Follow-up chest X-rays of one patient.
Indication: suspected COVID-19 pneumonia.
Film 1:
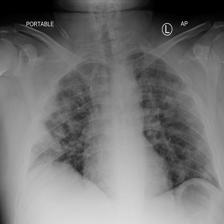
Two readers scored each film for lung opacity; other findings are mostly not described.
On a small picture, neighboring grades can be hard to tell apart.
Right lung: mixed opacity, mostly ground-glass, involving 51–100% (readers differ). Left lung: one reader saw mixed opacity, mostly ground-glass, involving 51–75%; the other saw ground-glass opacity, involving over 75%.
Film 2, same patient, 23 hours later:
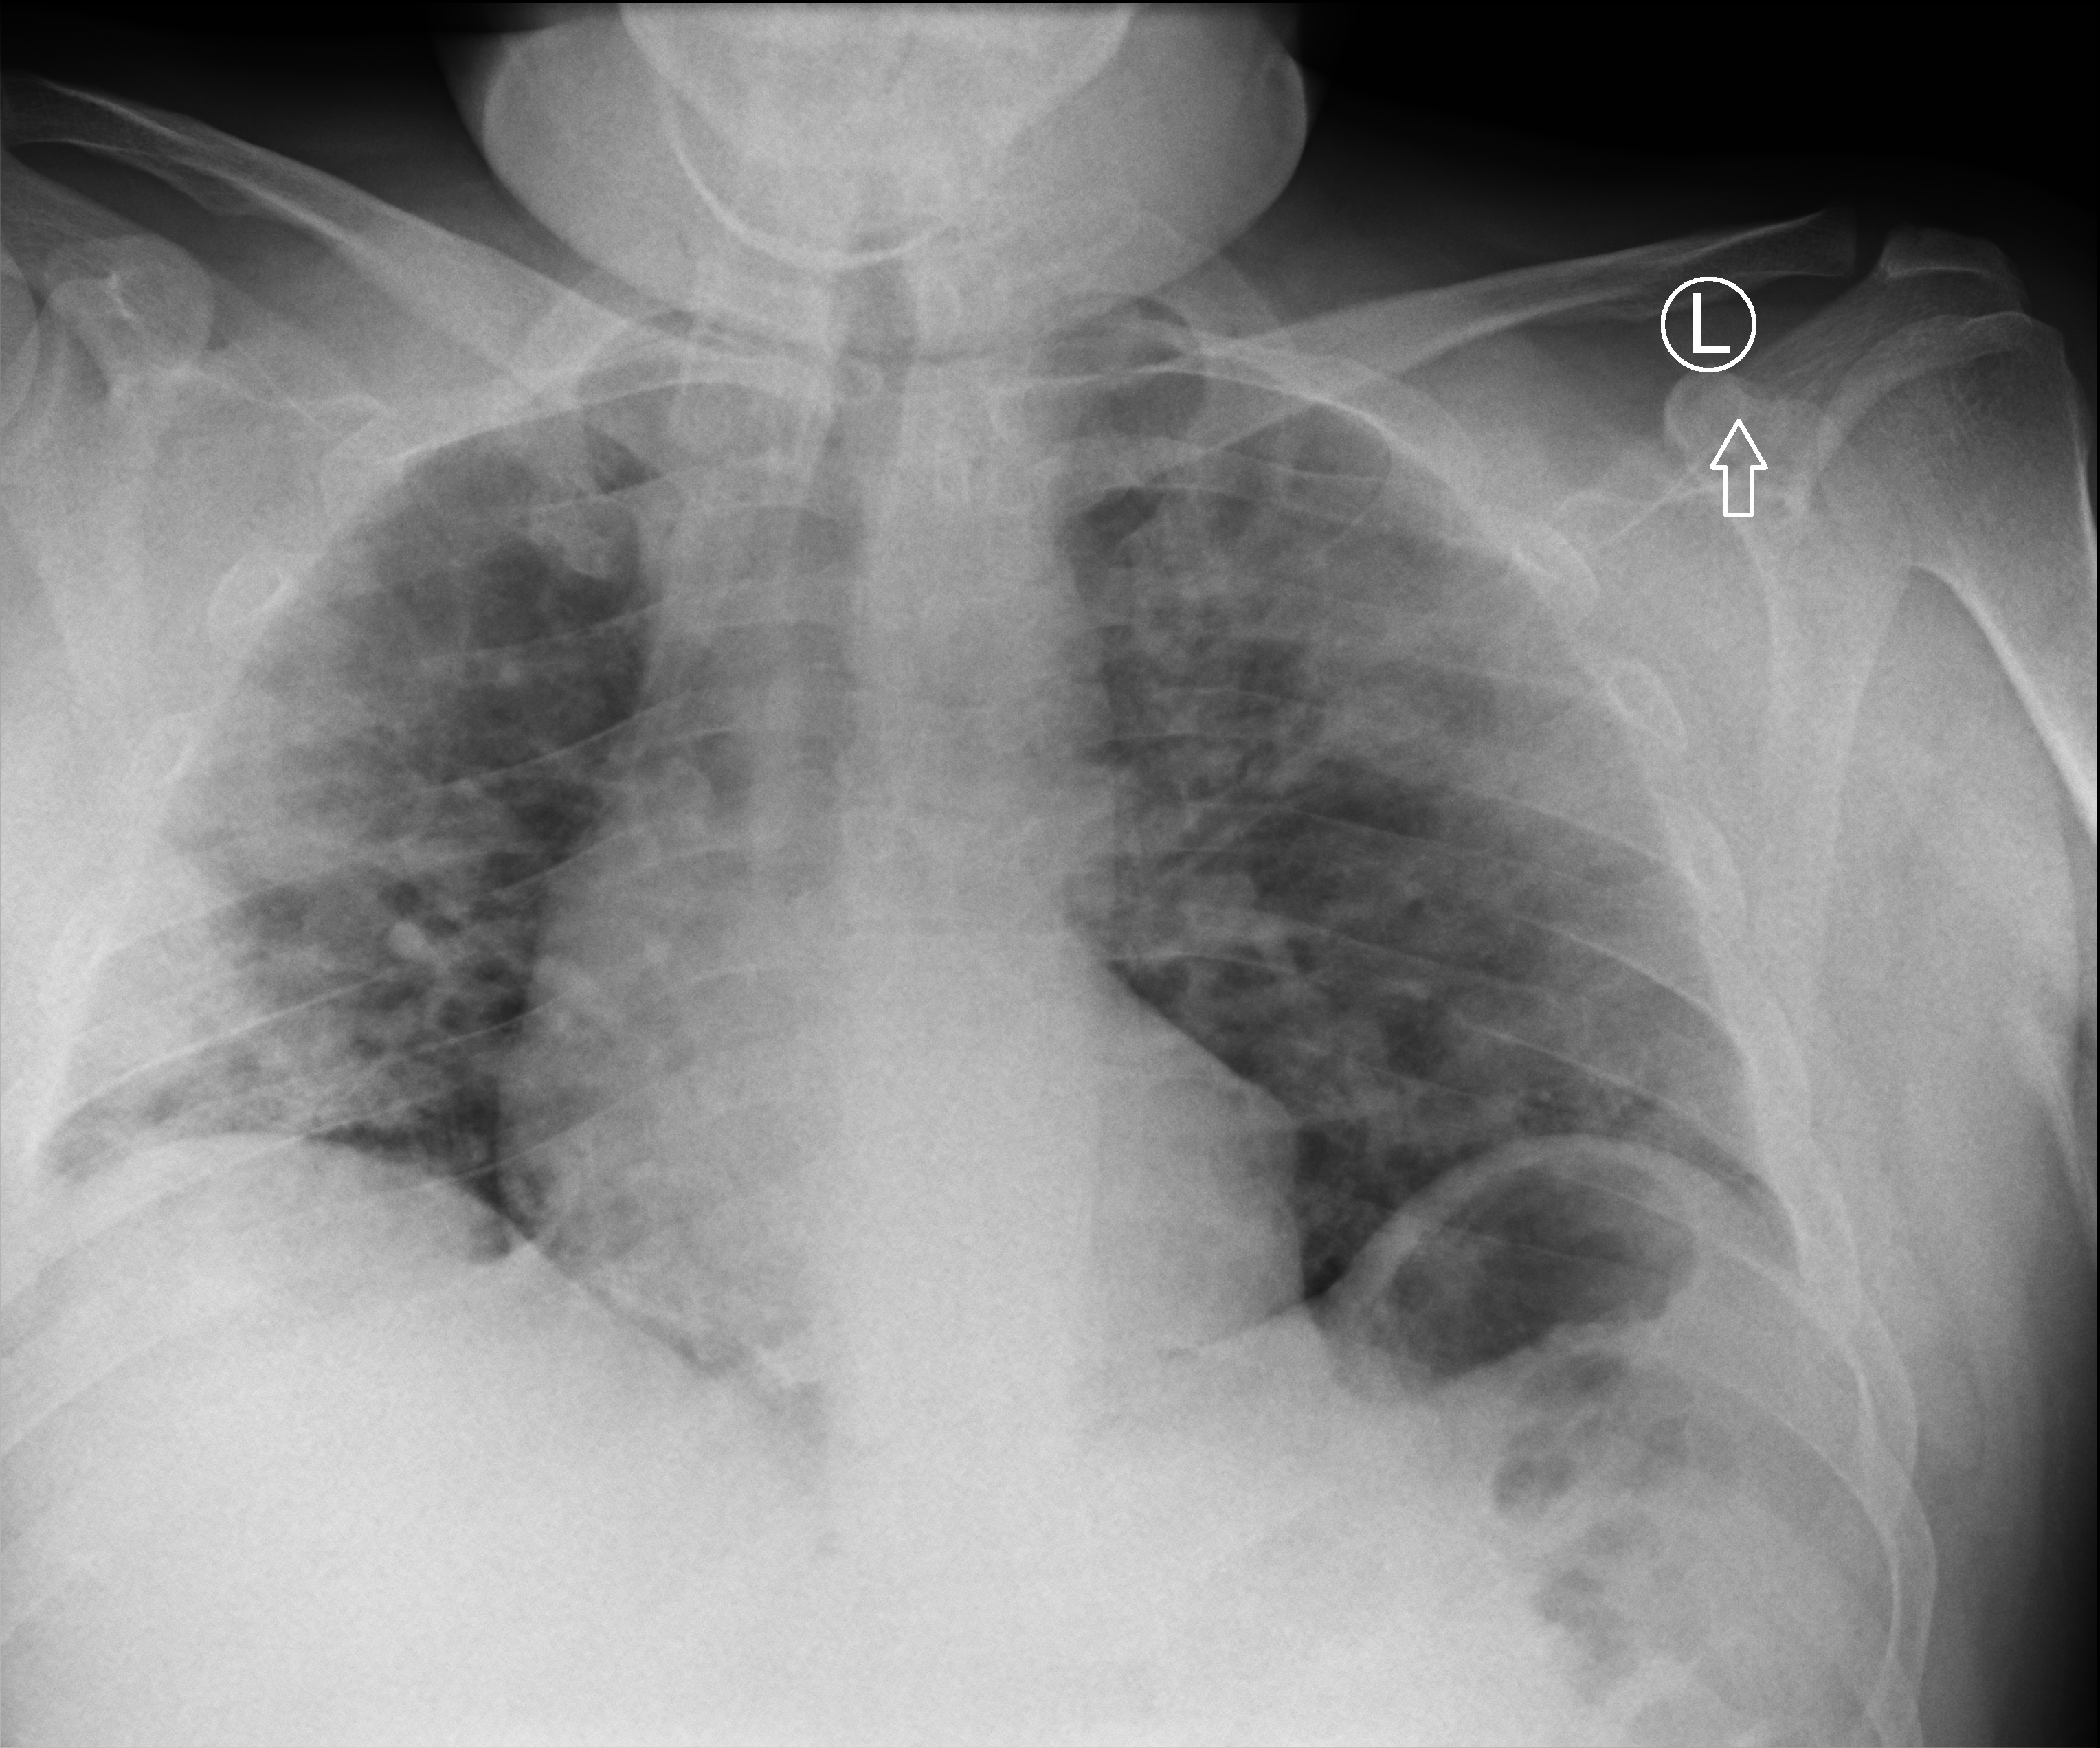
Right lung: mixed opacity, mostly ground-glass, involving 51–100% (readers differ). Left lung: ground-glass opacity, involving 25–75% (readers differ).
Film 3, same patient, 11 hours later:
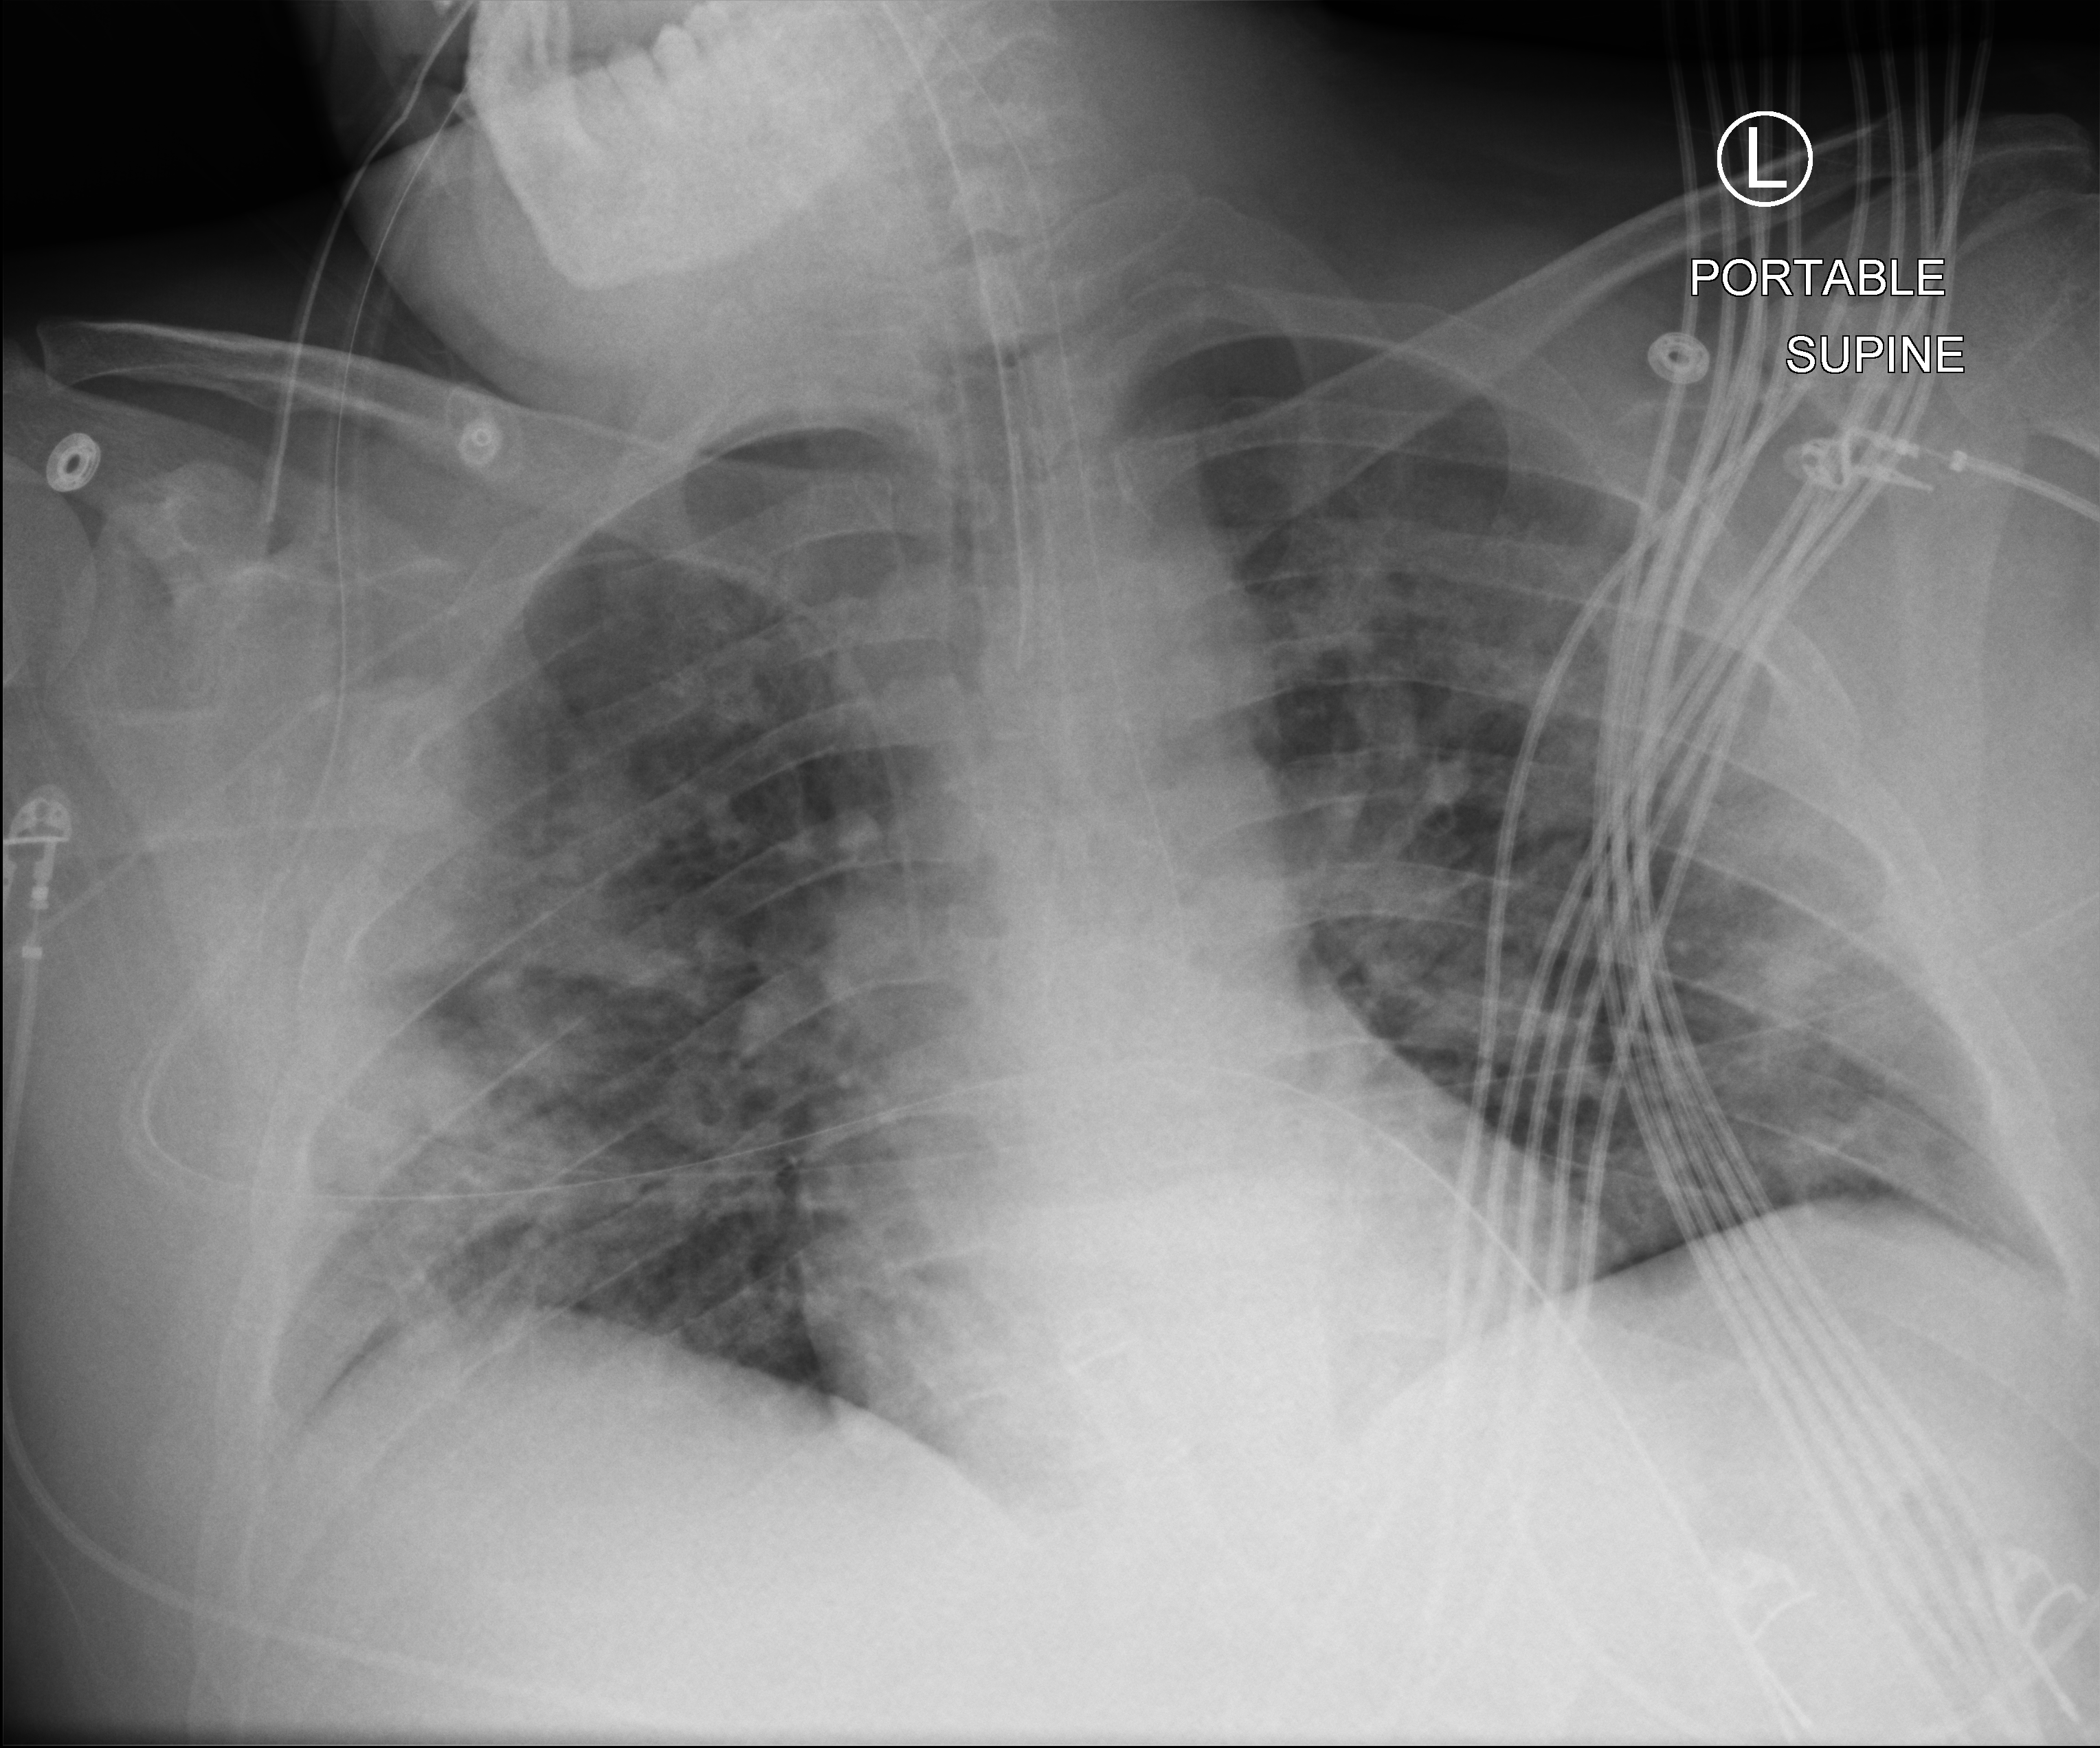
Right lung: mixed opacity, mostly ground-glass, involving 51–100% (readers differ). Left lung: ground-glass opacity, involving 51–75%.
Mean total extent fell from 7 of 8 on the first film to 6.5 on the last.